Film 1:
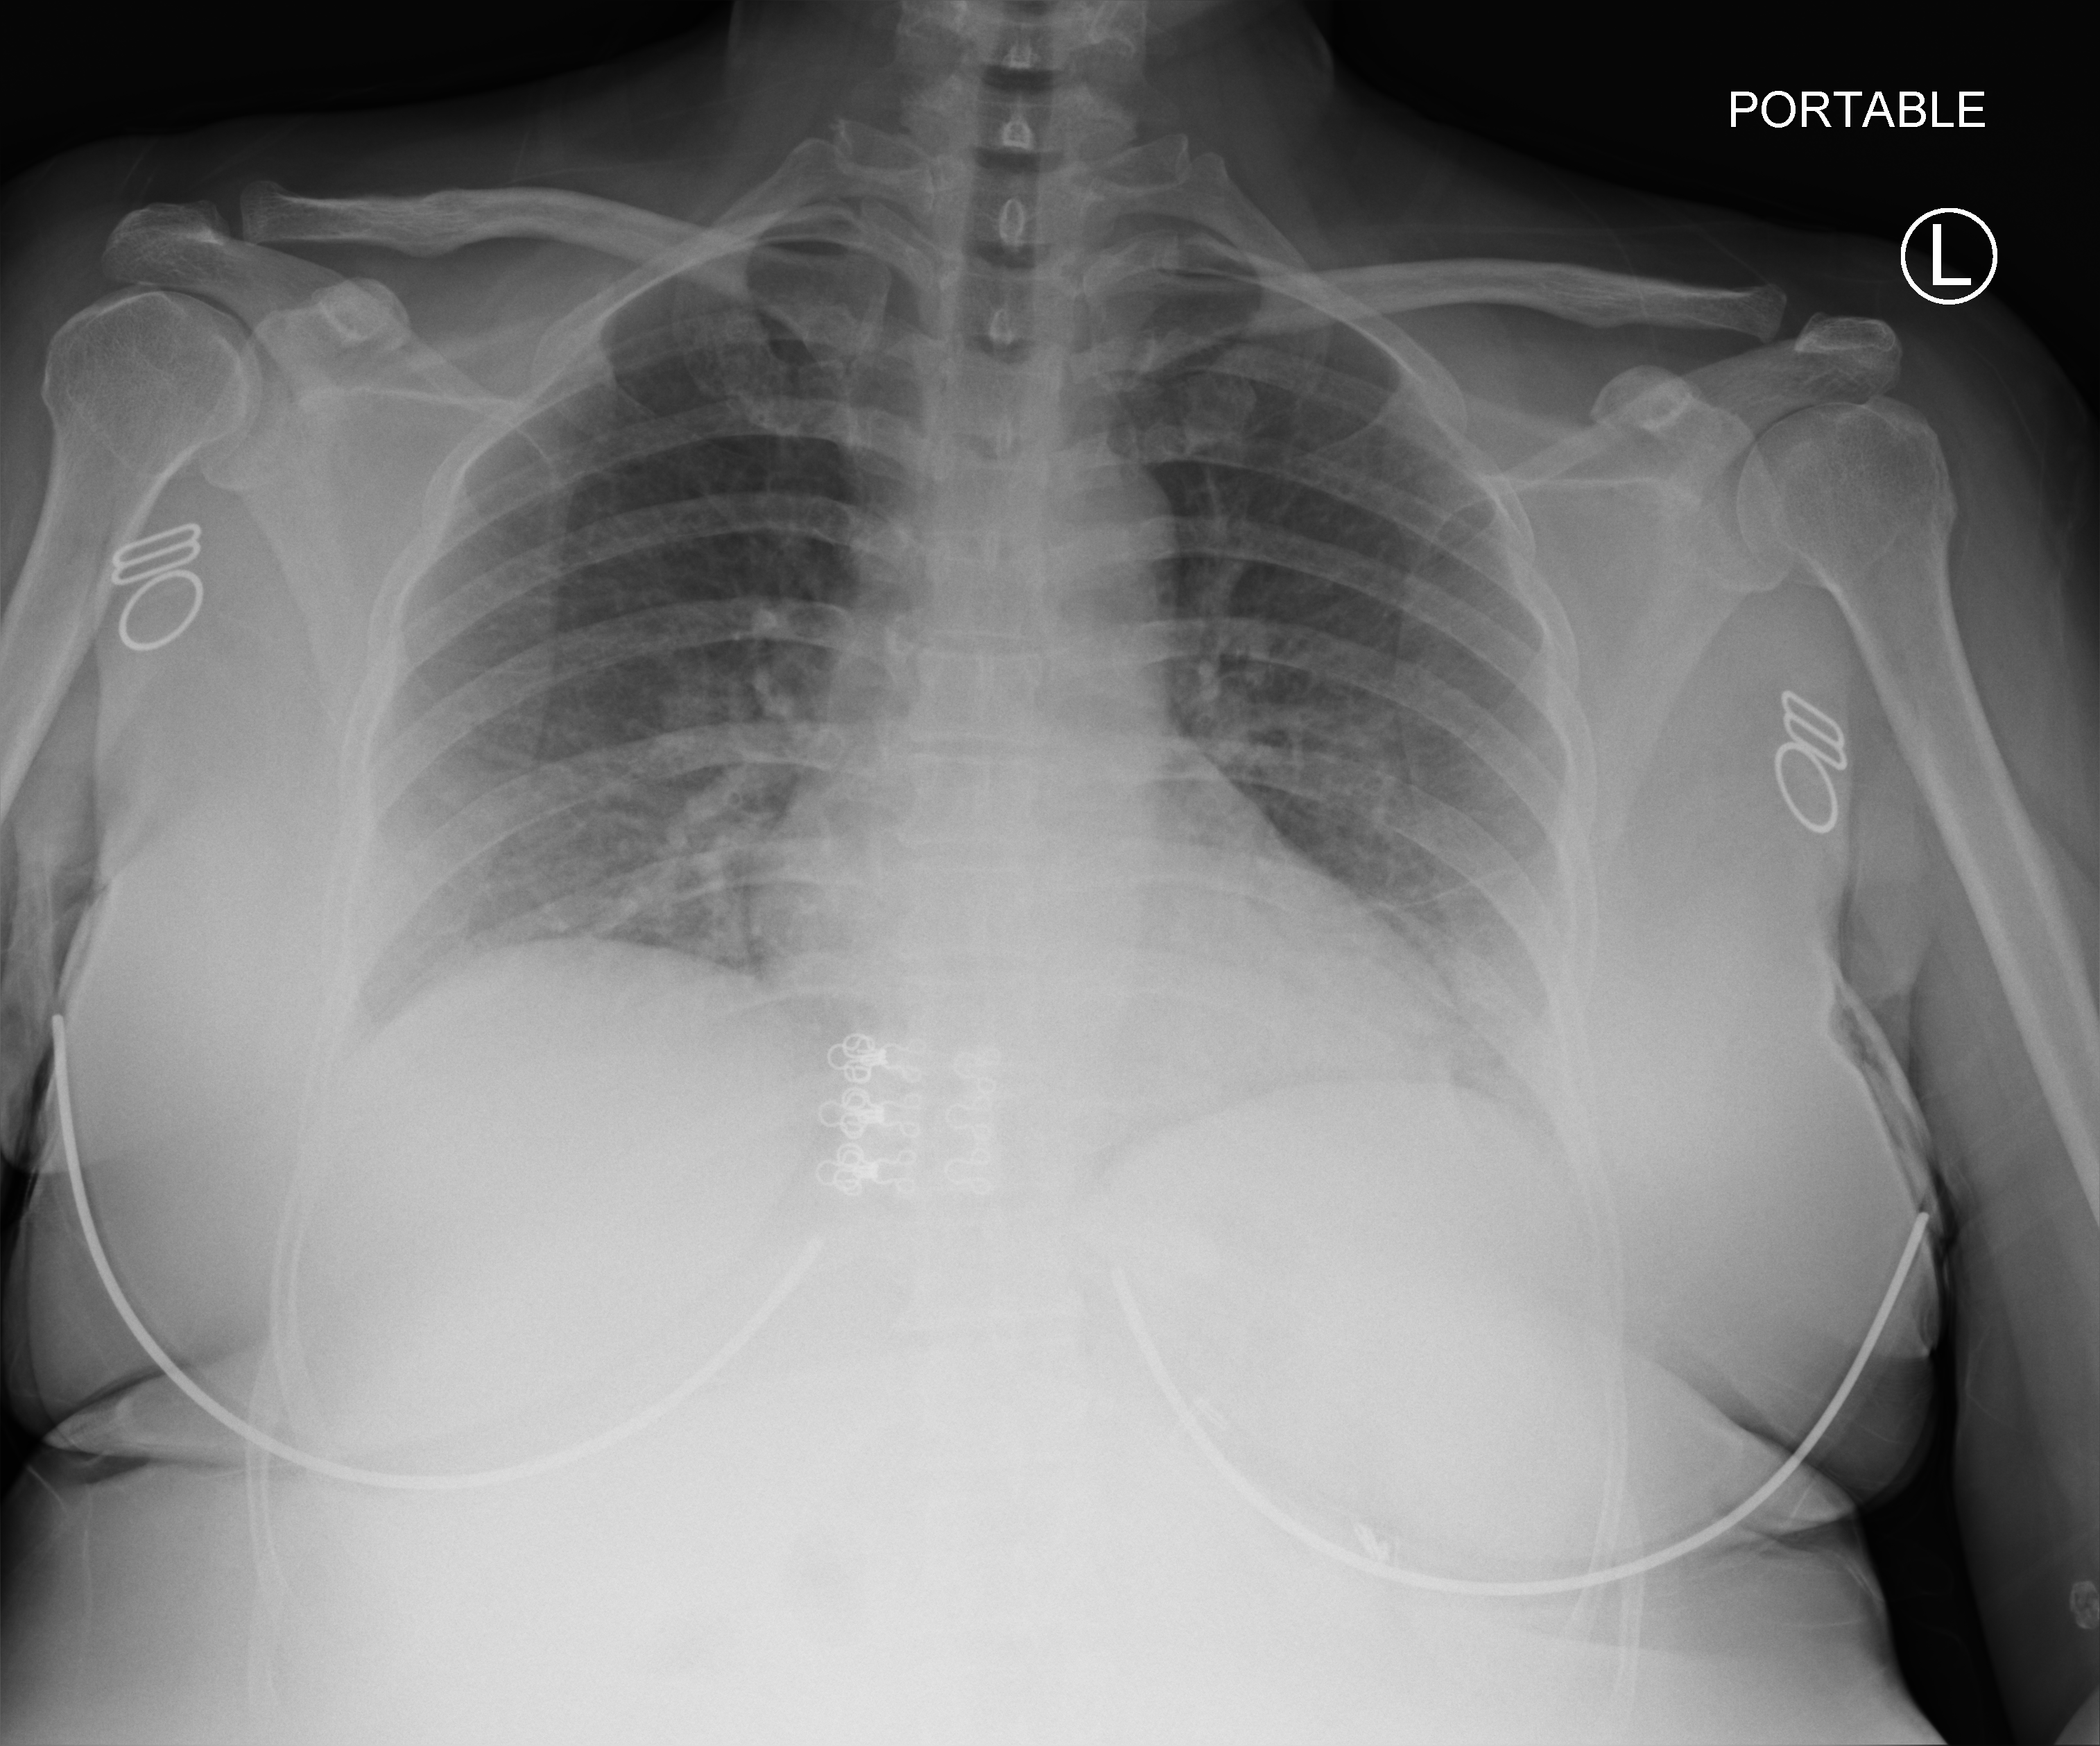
Chest X-ray, frontal view.
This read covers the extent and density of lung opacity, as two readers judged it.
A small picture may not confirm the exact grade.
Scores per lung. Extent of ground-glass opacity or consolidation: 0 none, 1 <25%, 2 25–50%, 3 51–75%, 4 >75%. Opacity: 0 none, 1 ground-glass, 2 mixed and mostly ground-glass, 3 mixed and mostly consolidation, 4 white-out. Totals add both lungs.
{"reads": [{"right_extent": 1, "right_opacity": 1, "left_extent": 1, "left_opacity": 1}, {"right_extent": 1, "right_opacity": 1, "left_extent": 1, "left_opacity": 1}]}
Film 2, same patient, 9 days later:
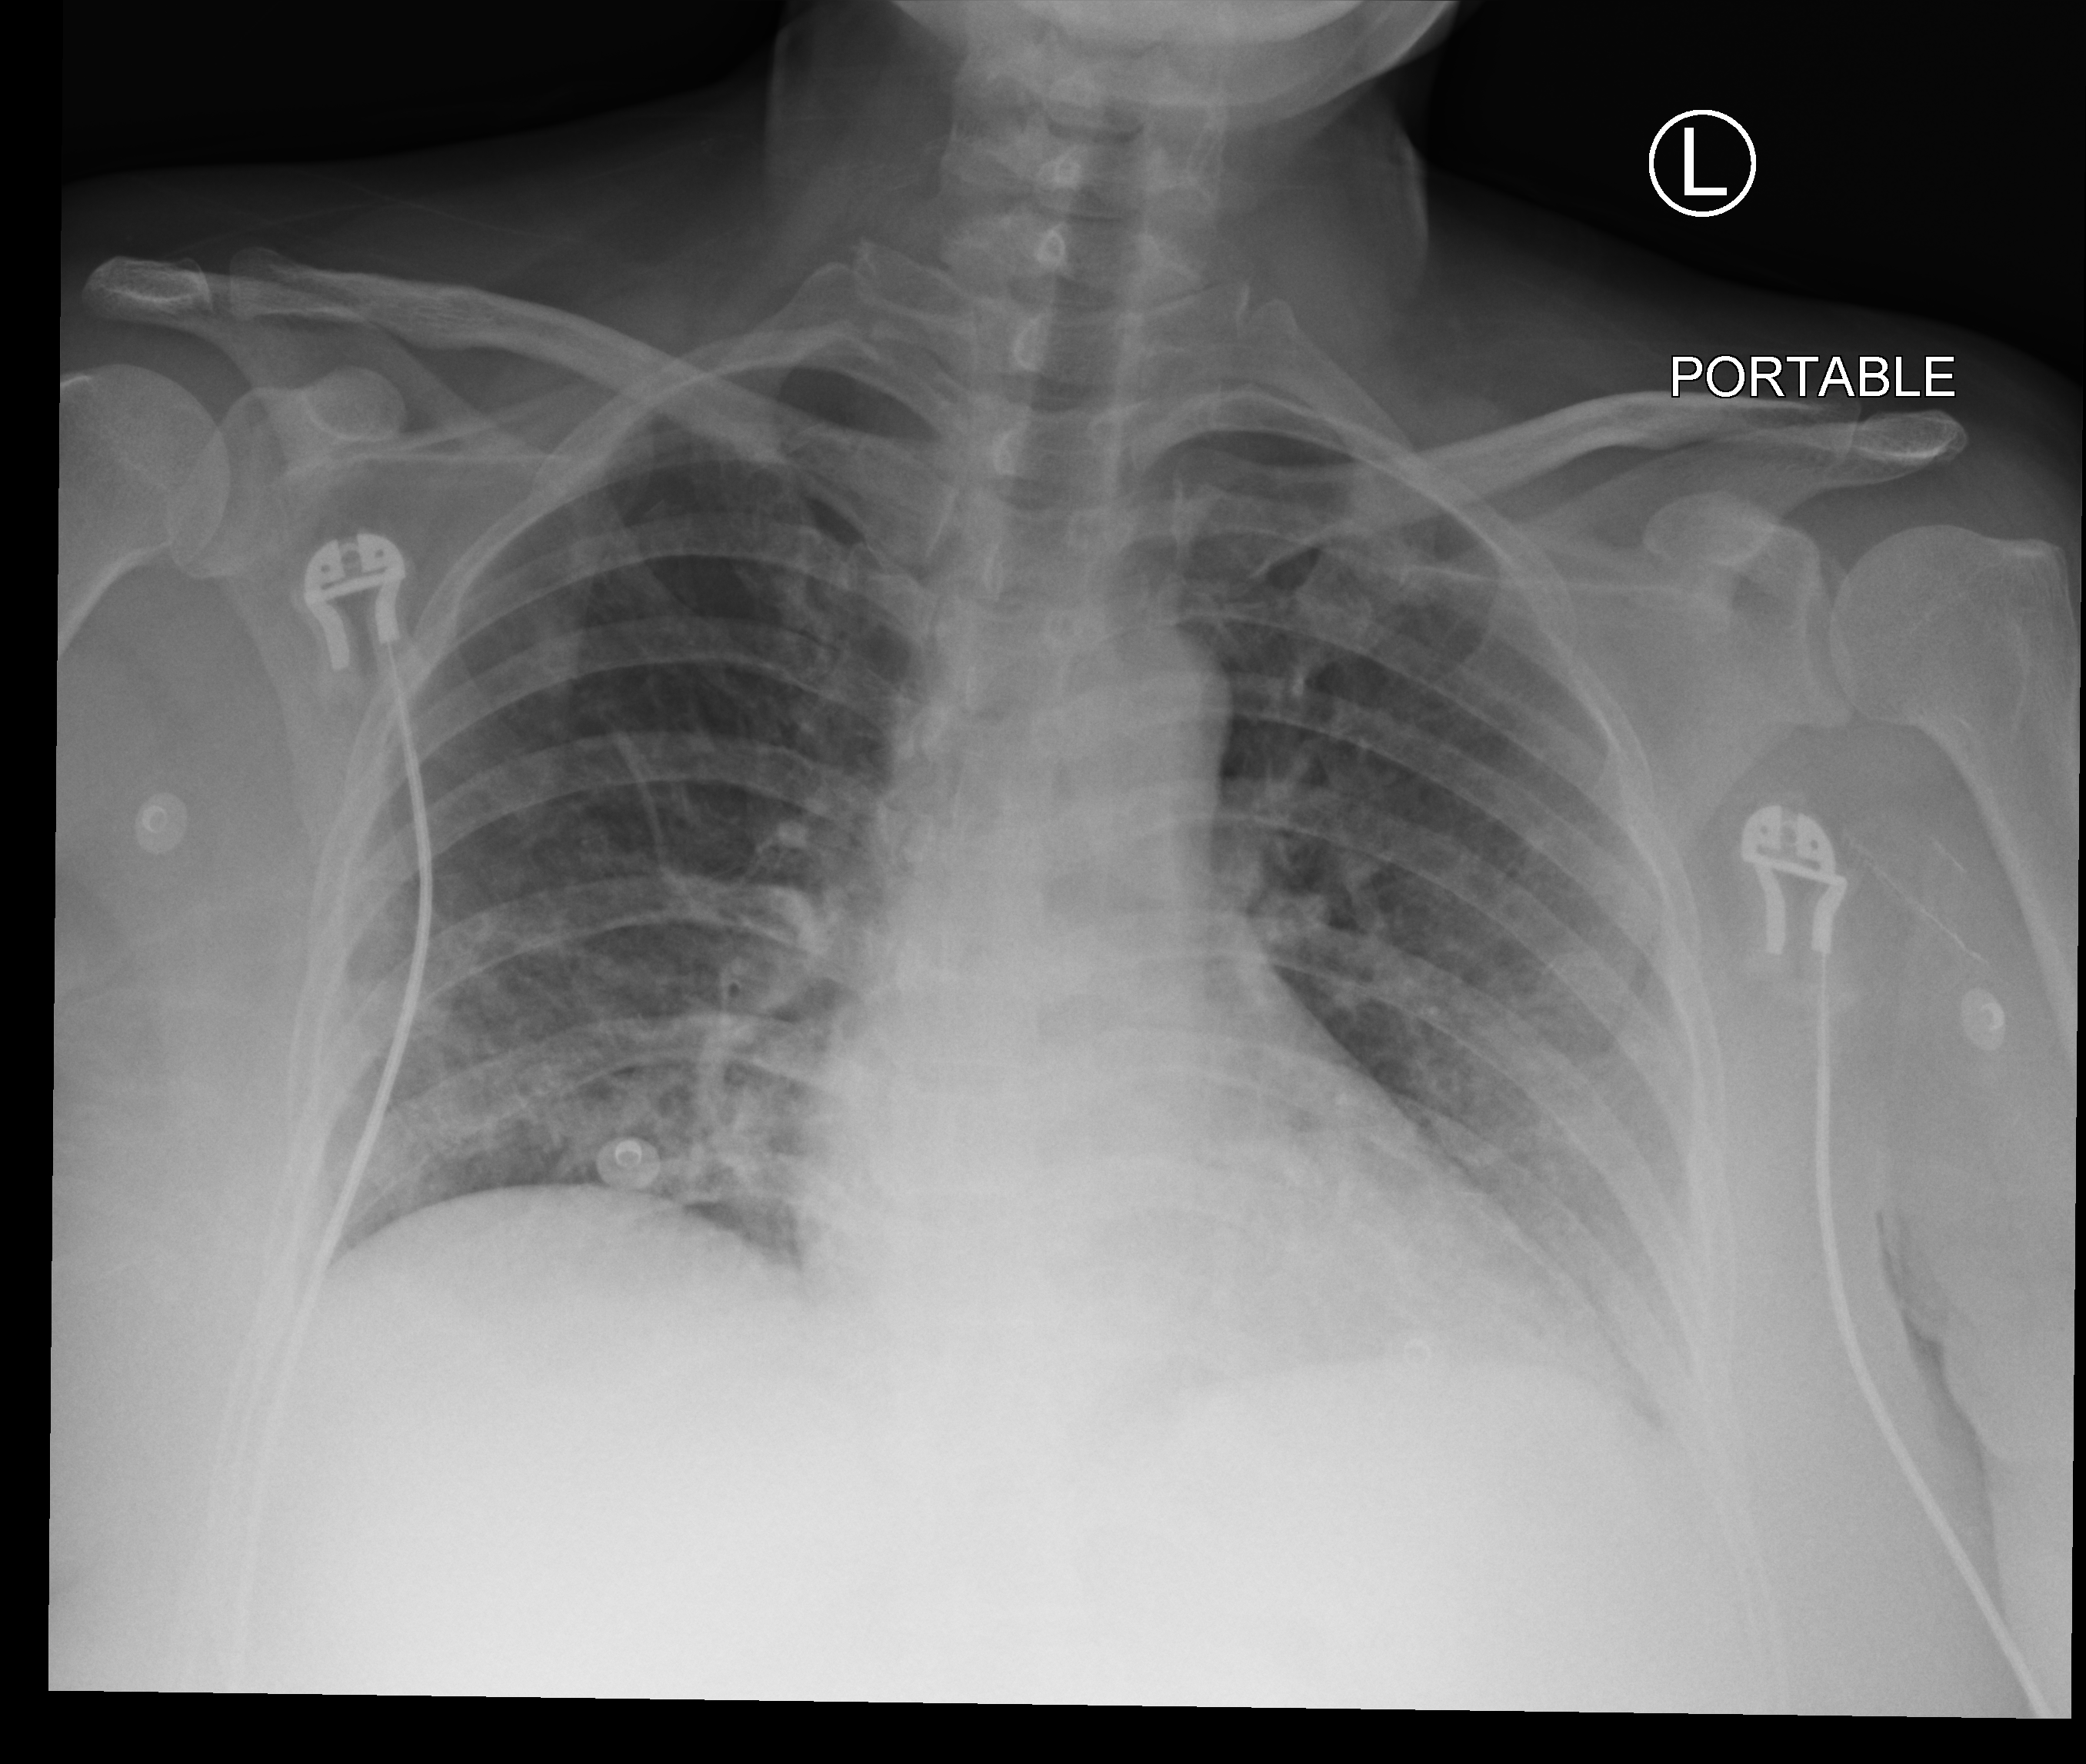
{"reads": [{"right_extent": 2, "right_opacity": 1, "left_extent": 2, "left_opacity": 1}, {"right_extent": 1, "right_opacity": 2, "left_extent": 2, "left_opacity": 2}]}
Mean total extent rose from 2 of 8 on the first film to 3.5 on the last.